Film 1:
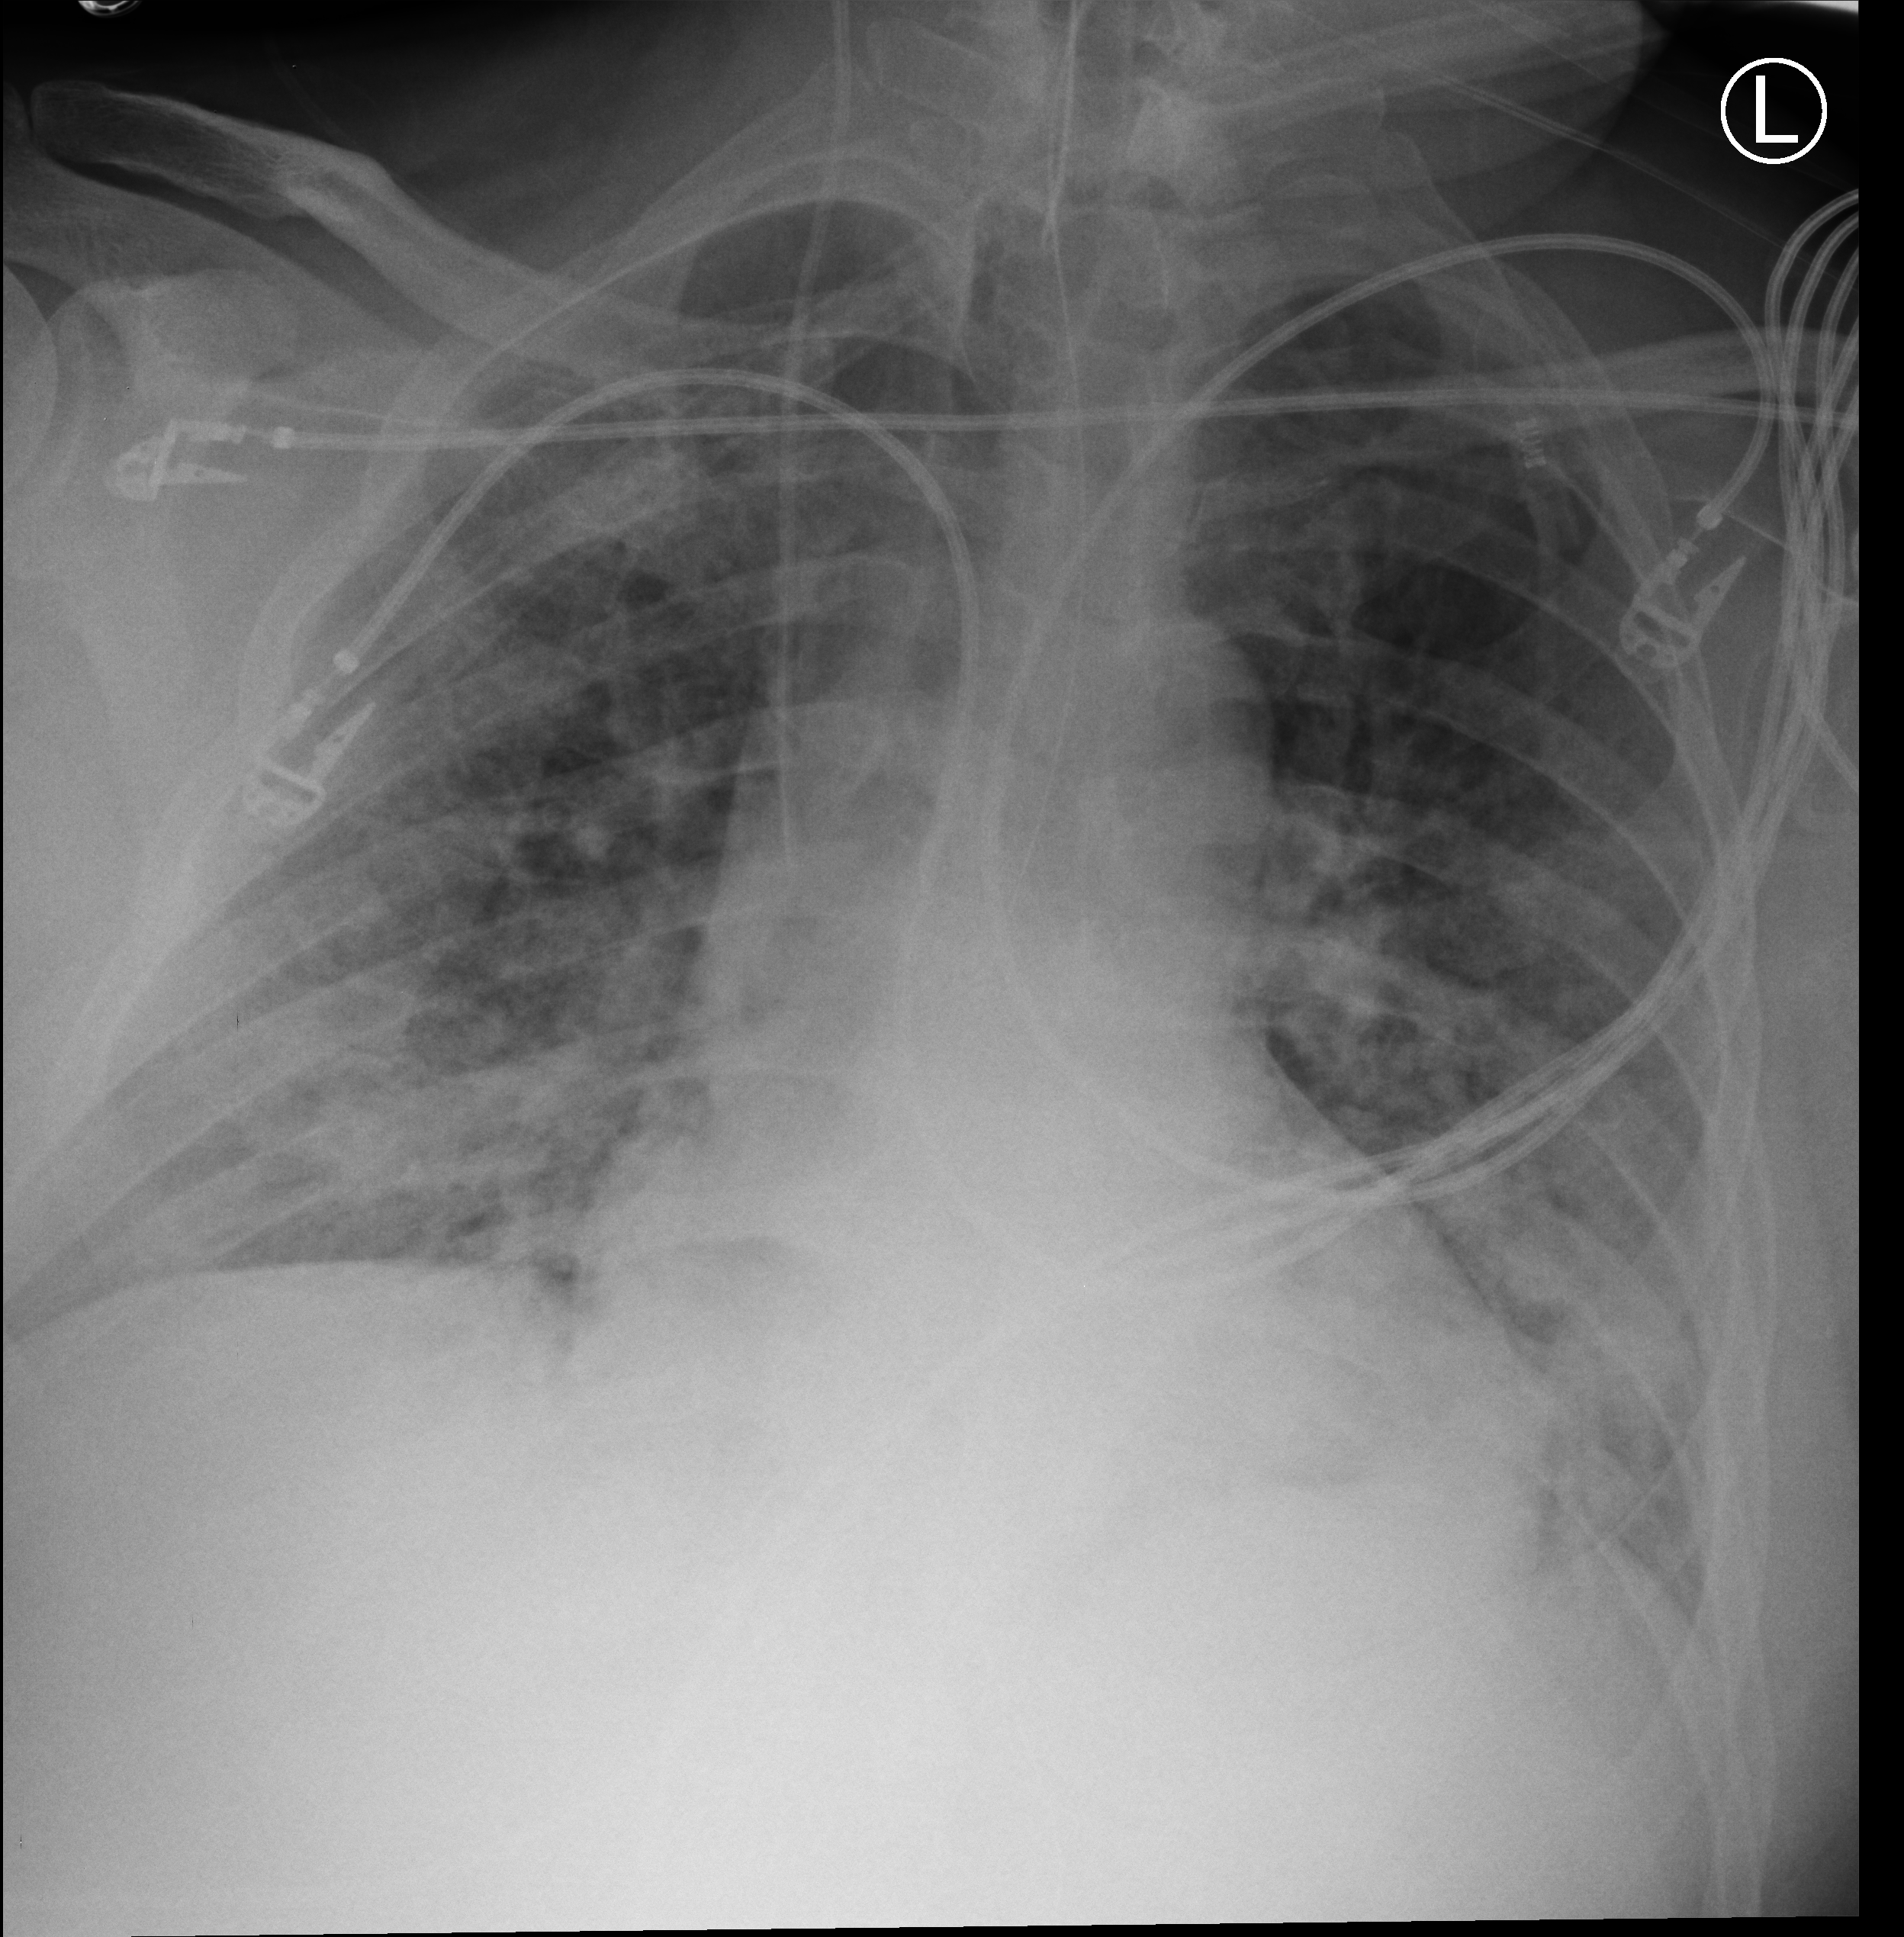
Frontal chest film.
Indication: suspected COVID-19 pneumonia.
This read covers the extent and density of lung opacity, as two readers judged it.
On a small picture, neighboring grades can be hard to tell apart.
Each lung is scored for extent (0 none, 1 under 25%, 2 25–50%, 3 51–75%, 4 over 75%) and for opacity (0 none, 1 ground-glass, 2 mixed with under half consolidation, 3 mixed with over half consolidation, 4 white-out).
{"reads": [{"right_extent": 2, "right_opacity": 1, "left_extent": 2, "left_opacity": 2}, {"right_extent": 2, "right_opacity": 1, "left_extent": 2, "left_opacity": 3}]}
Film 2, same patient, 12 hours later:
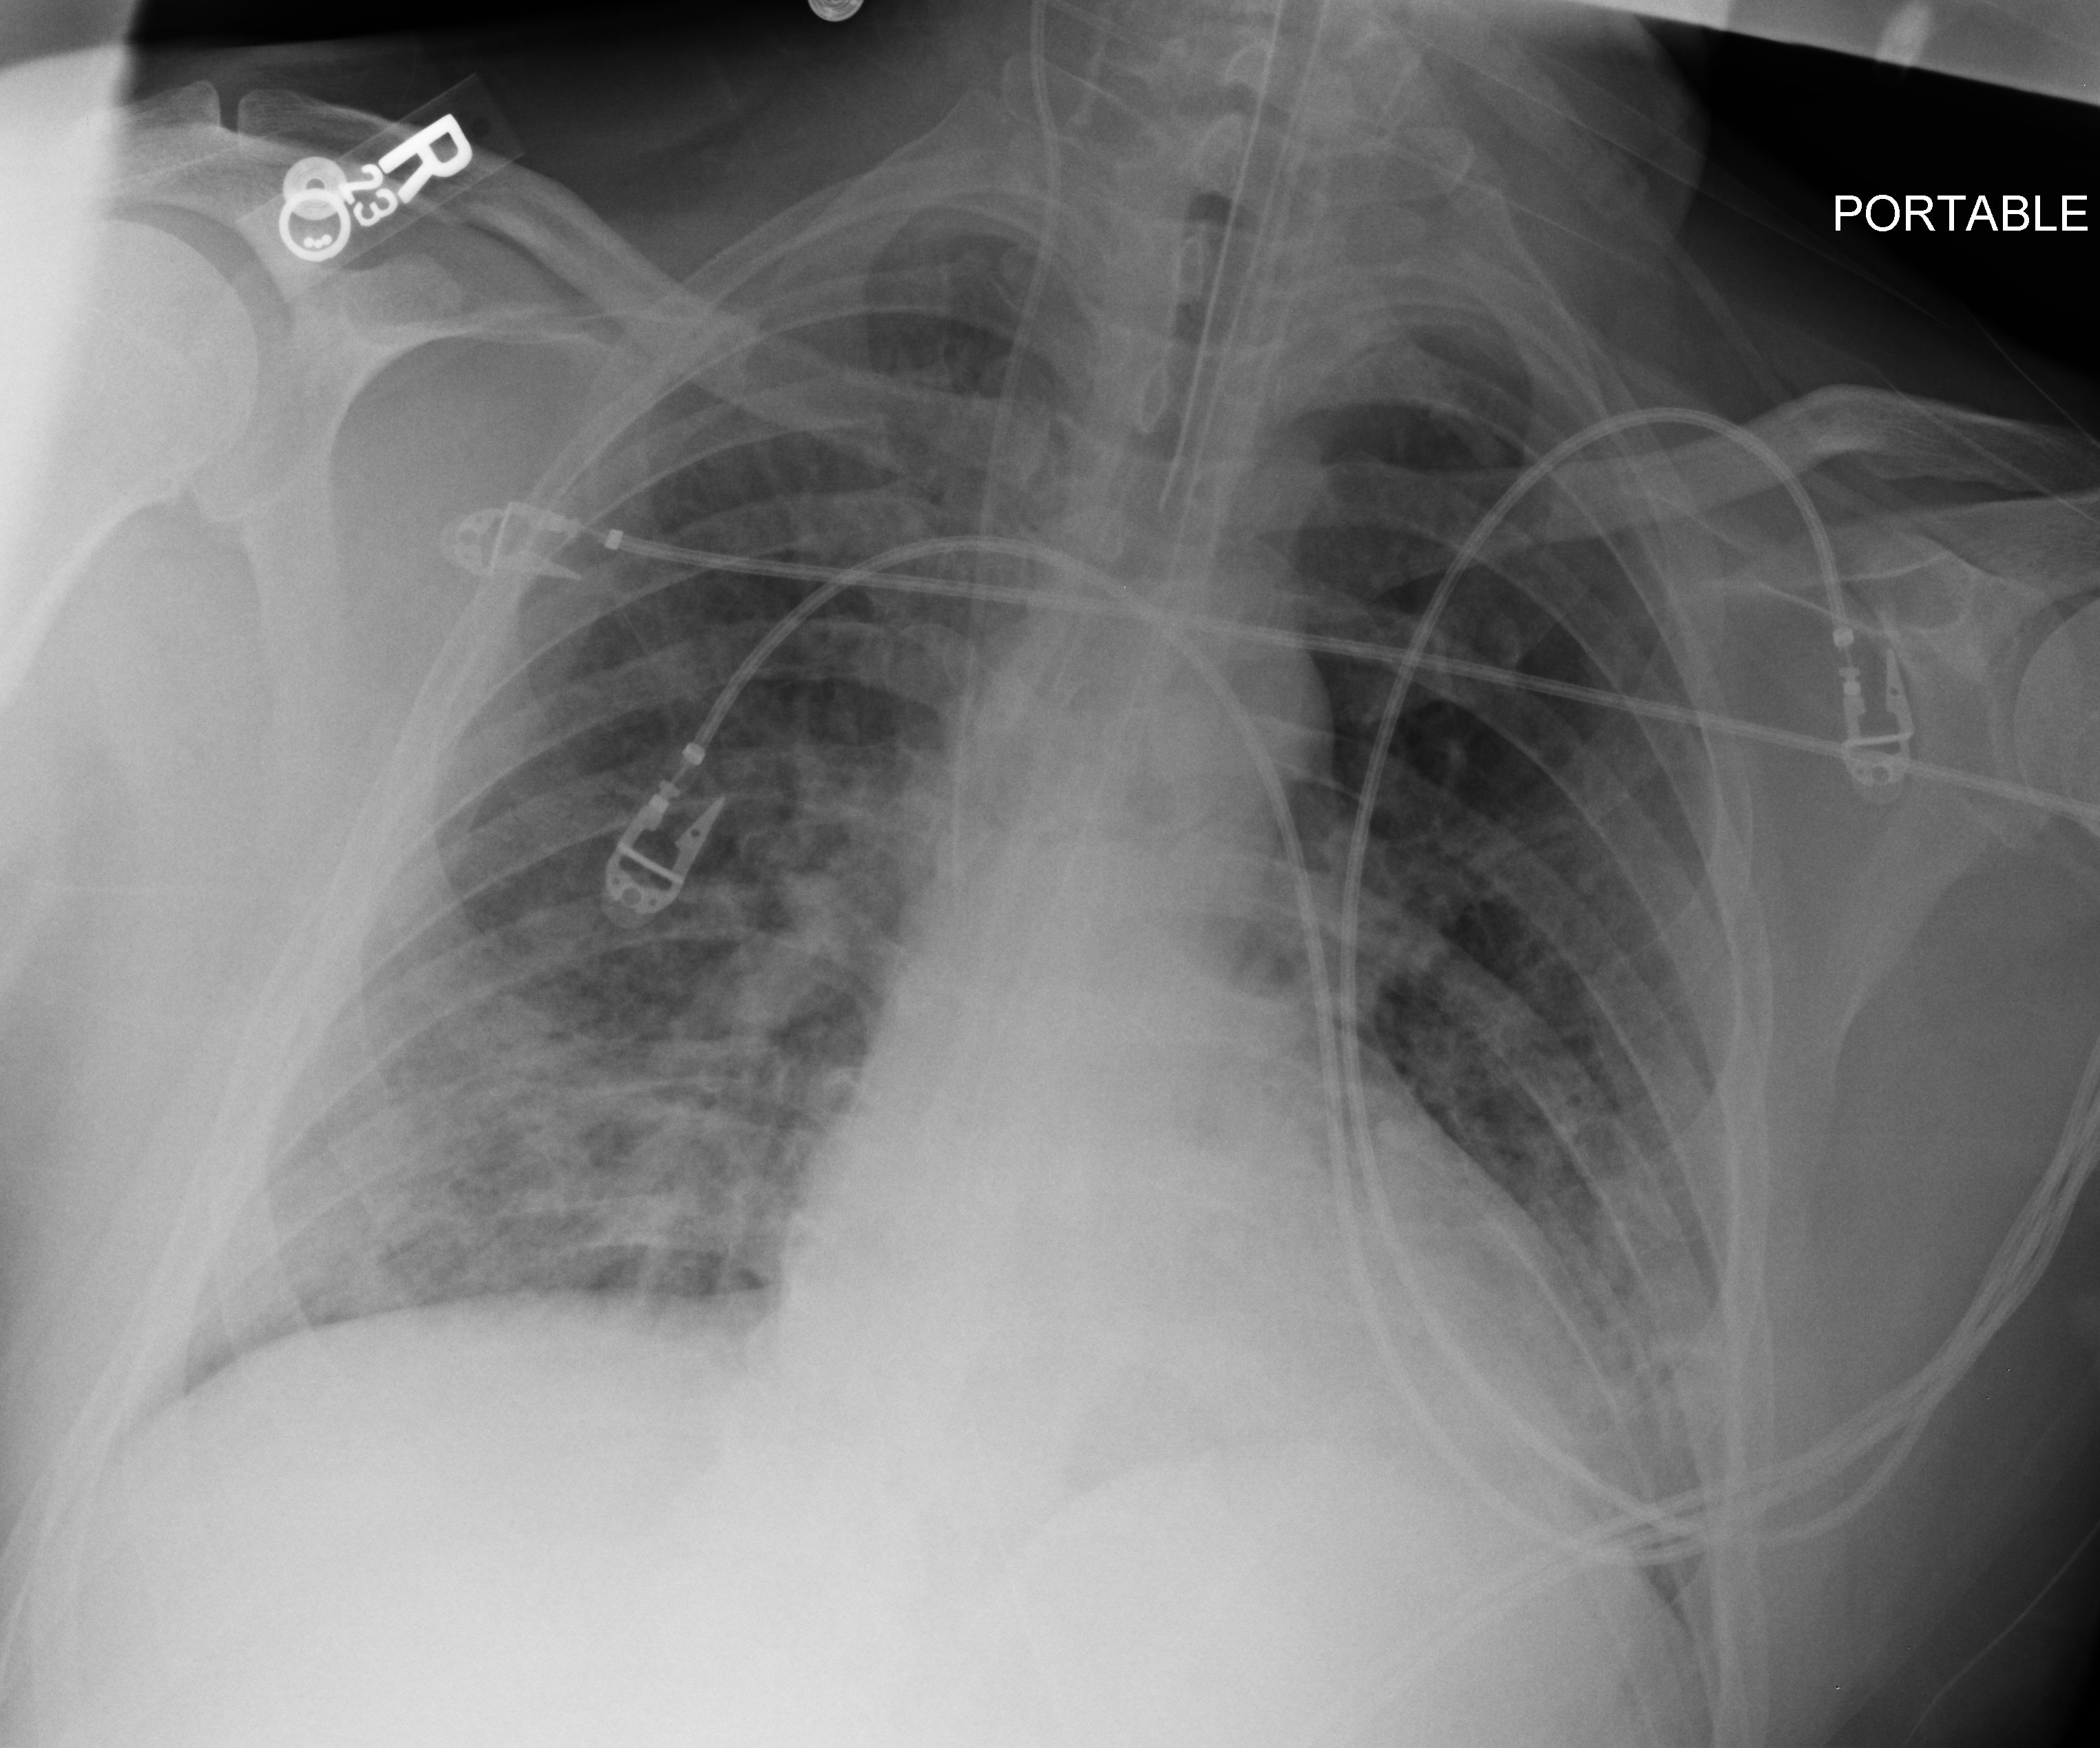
{"reads": [{"right_extent": 2, "right_opacity": 1, "left_extent": 2, "left_opacity": 1}, {"right_extent": 2, "right_opacity": 2, "left_extent": 2, "left_opacity": 2}]}
Mean total extent is 4 of 8 on both the first and the last film.